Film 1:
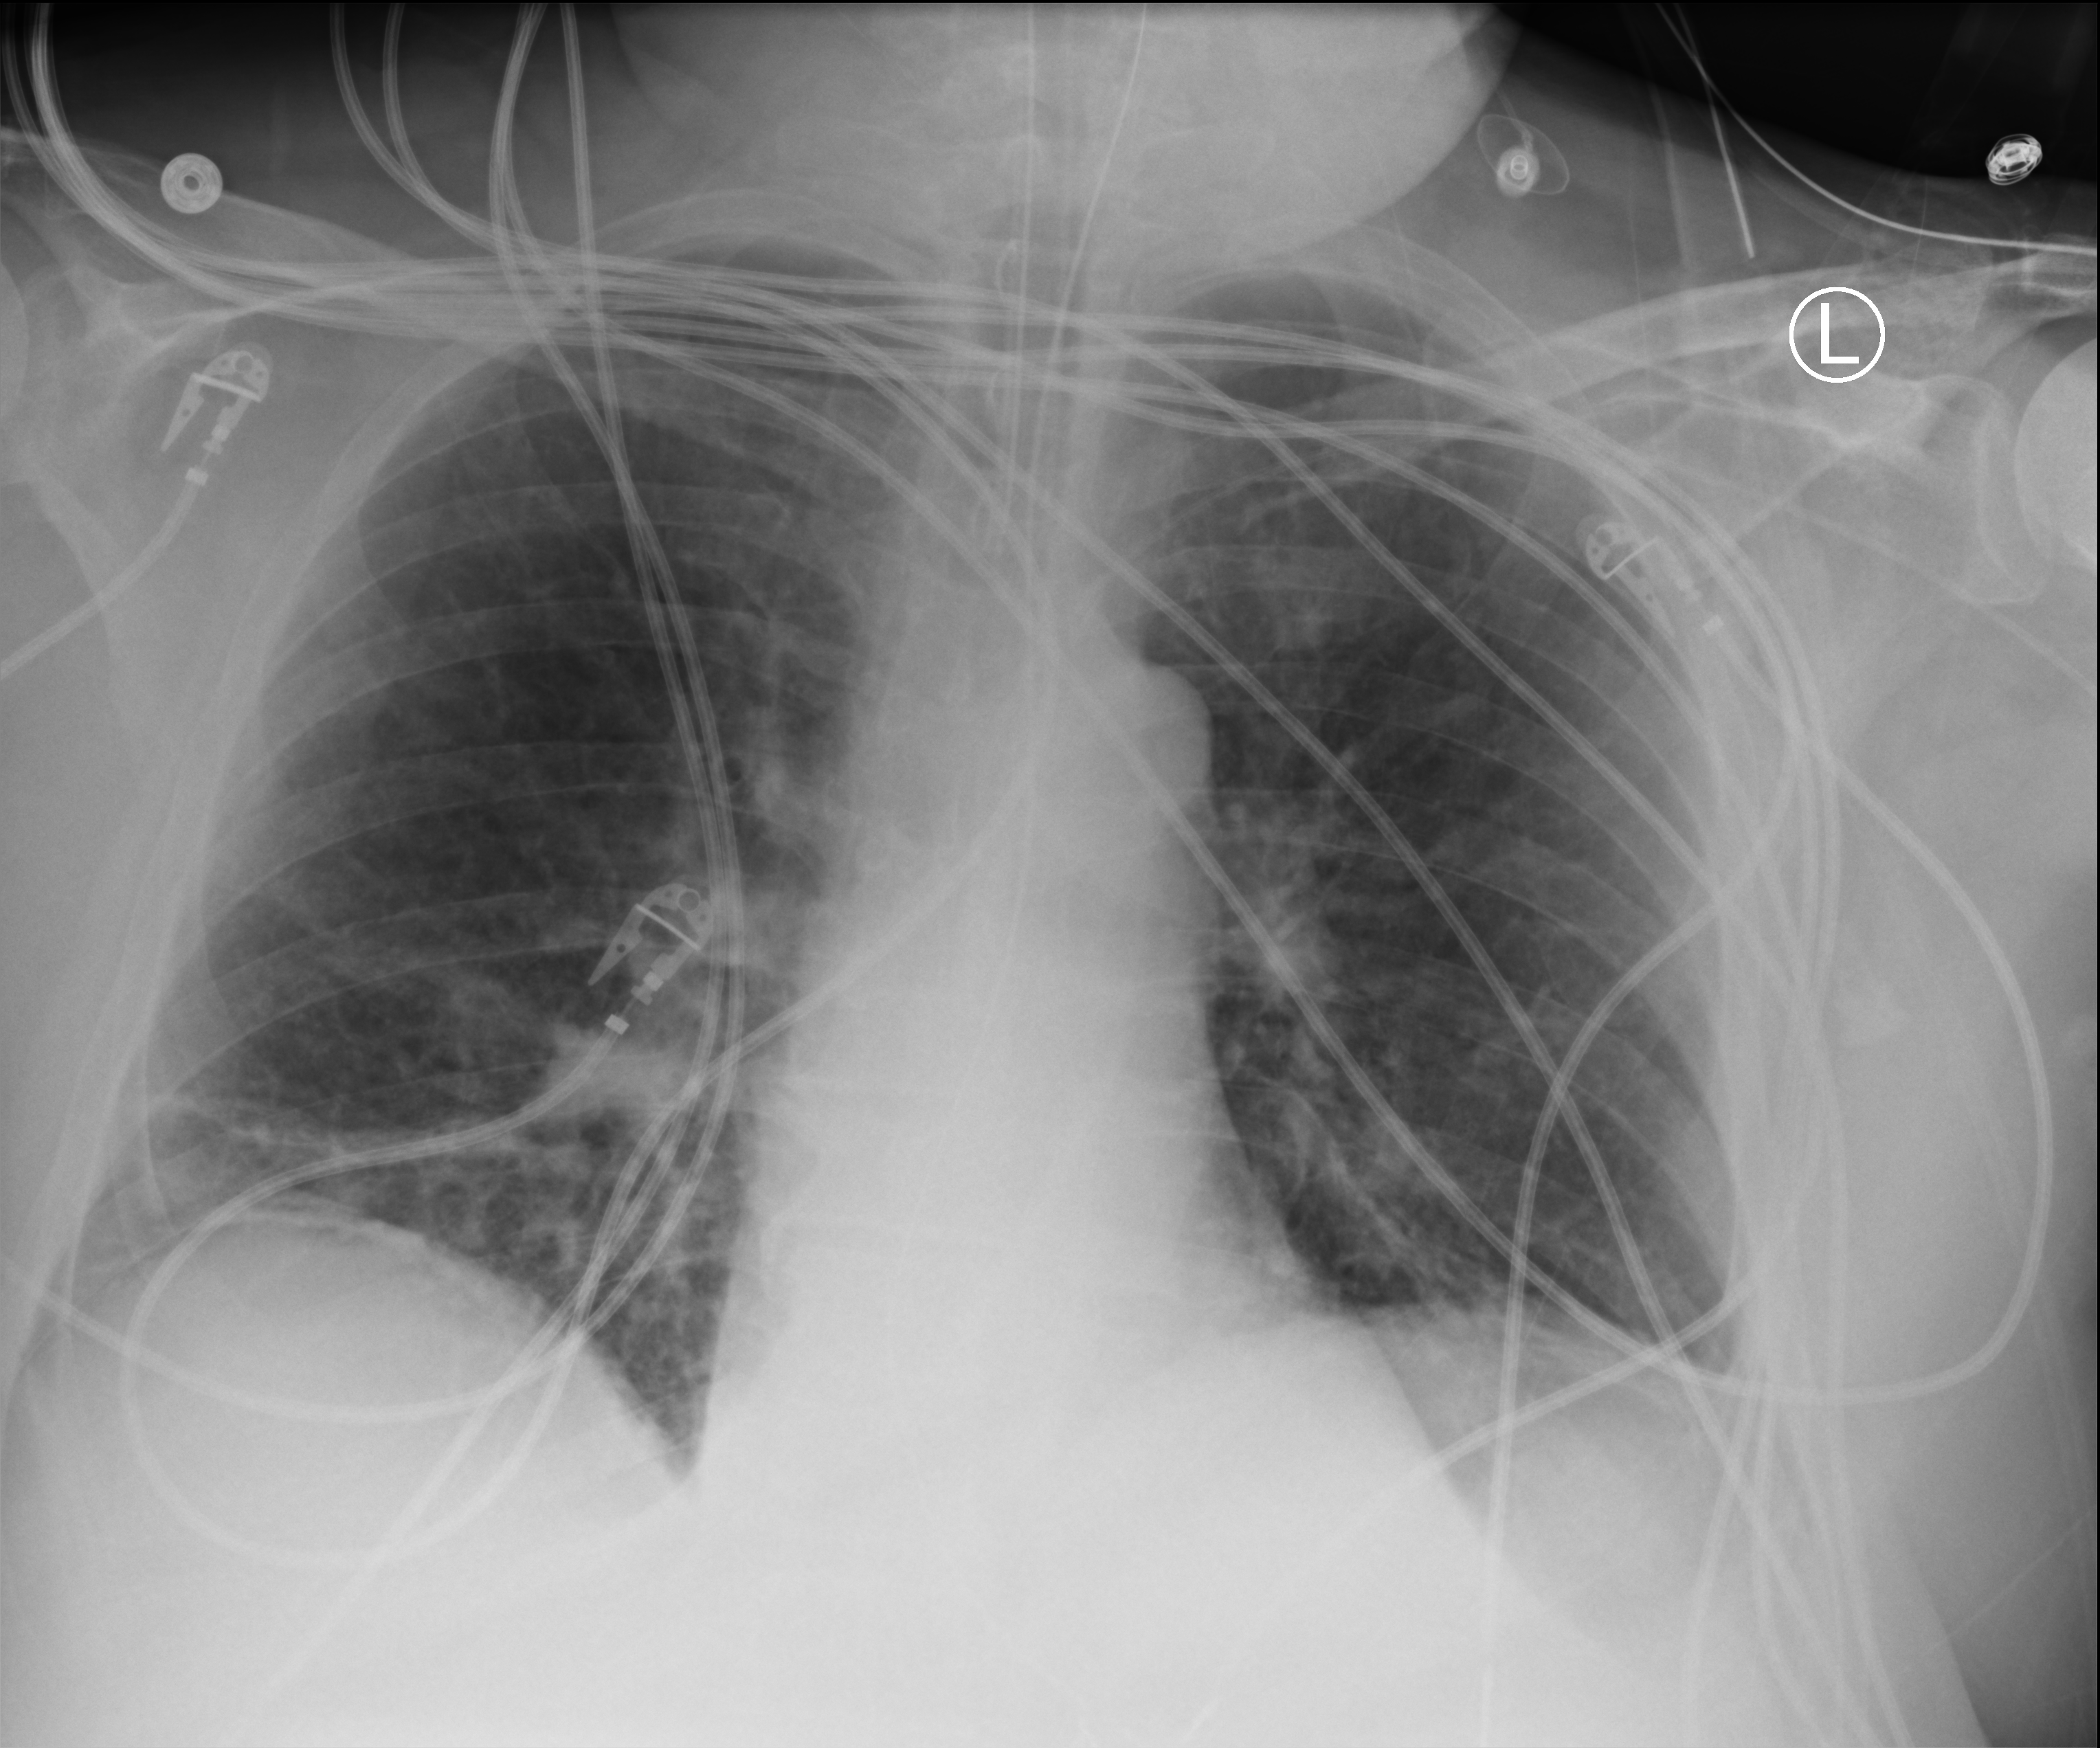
Chest X-ray, frontal view.
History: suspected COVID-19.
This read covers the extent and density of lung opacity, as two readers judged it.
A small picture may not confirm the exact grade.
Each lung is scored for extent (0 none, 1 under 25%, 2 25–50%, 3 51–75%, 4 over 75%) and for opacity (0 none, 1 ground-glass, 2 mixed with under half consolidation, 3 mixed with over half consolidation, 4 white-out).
Reader 1: extent right 1, left 0 (total 1); opacity right 1, left 0 (total 1).
Reader 2: extent right 1, left 1 (total 2); opacity right 1, left 2 (total 3).
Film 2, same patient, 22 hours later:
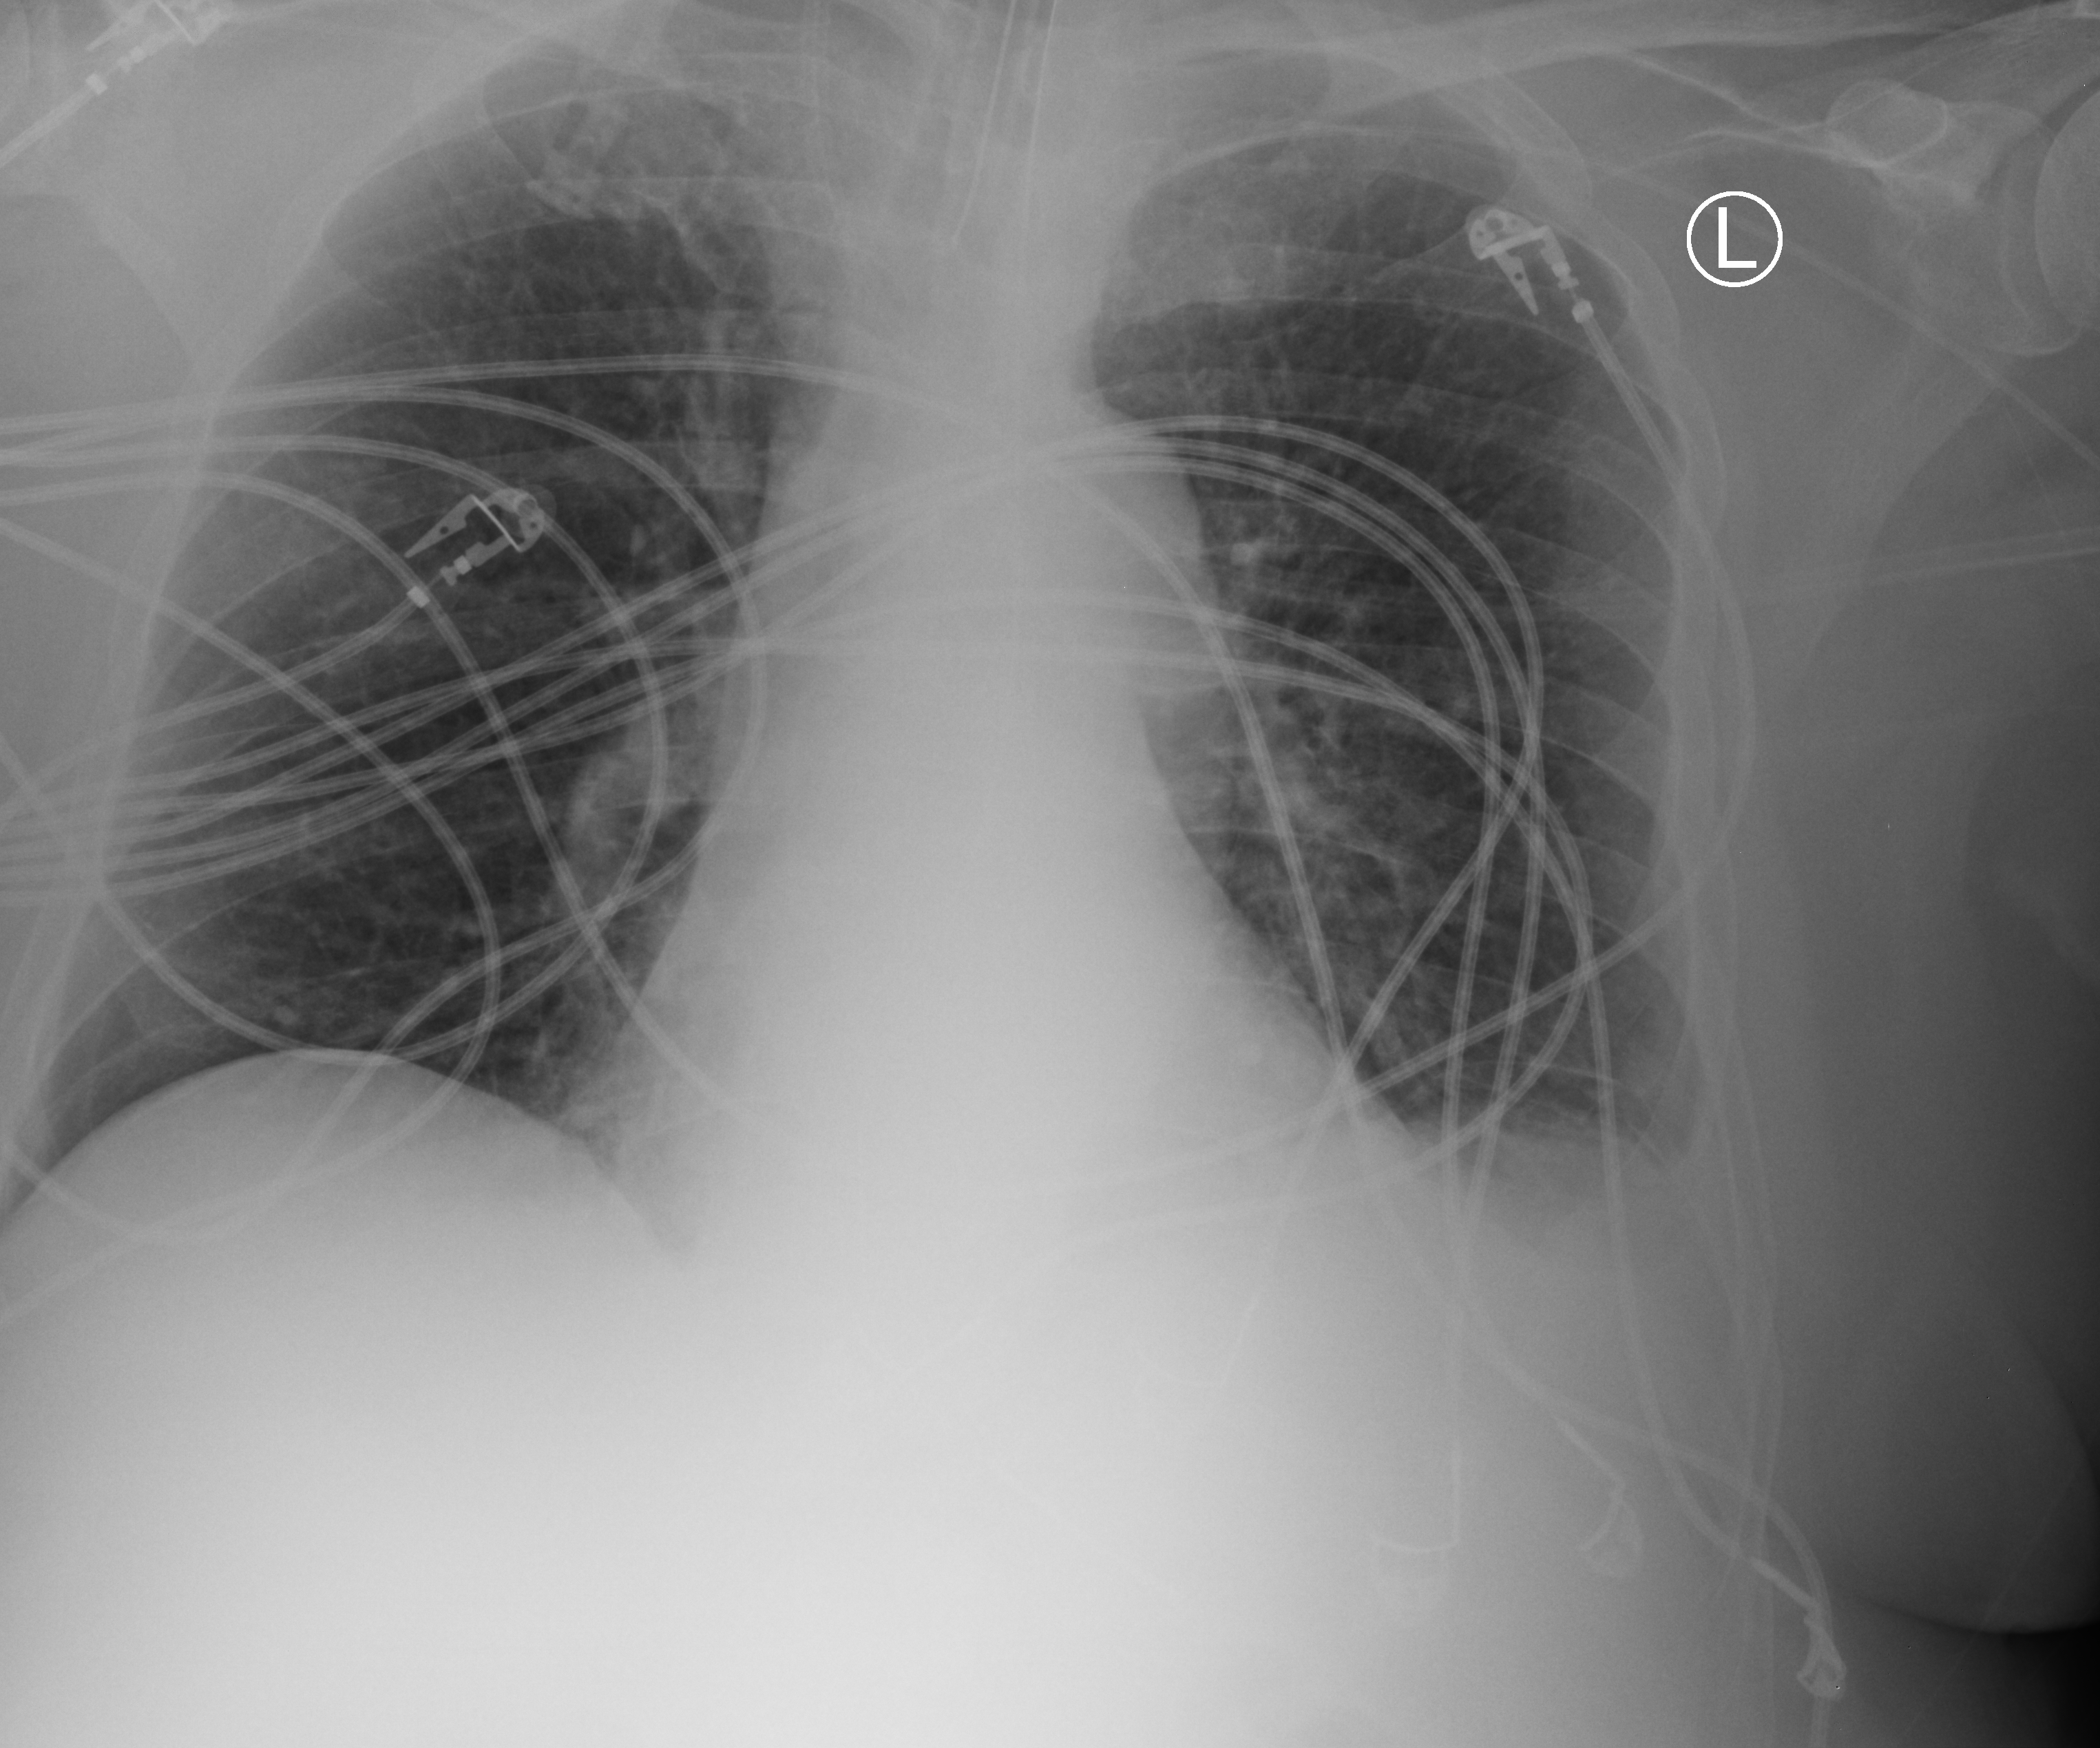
Reader 1: extent right 0, left 1 (total 1); opacity right 0, left 0 (total 0).
Reader 2: extent right 0, left 1 (total 1); opacity right 0, left 2 (total 2).
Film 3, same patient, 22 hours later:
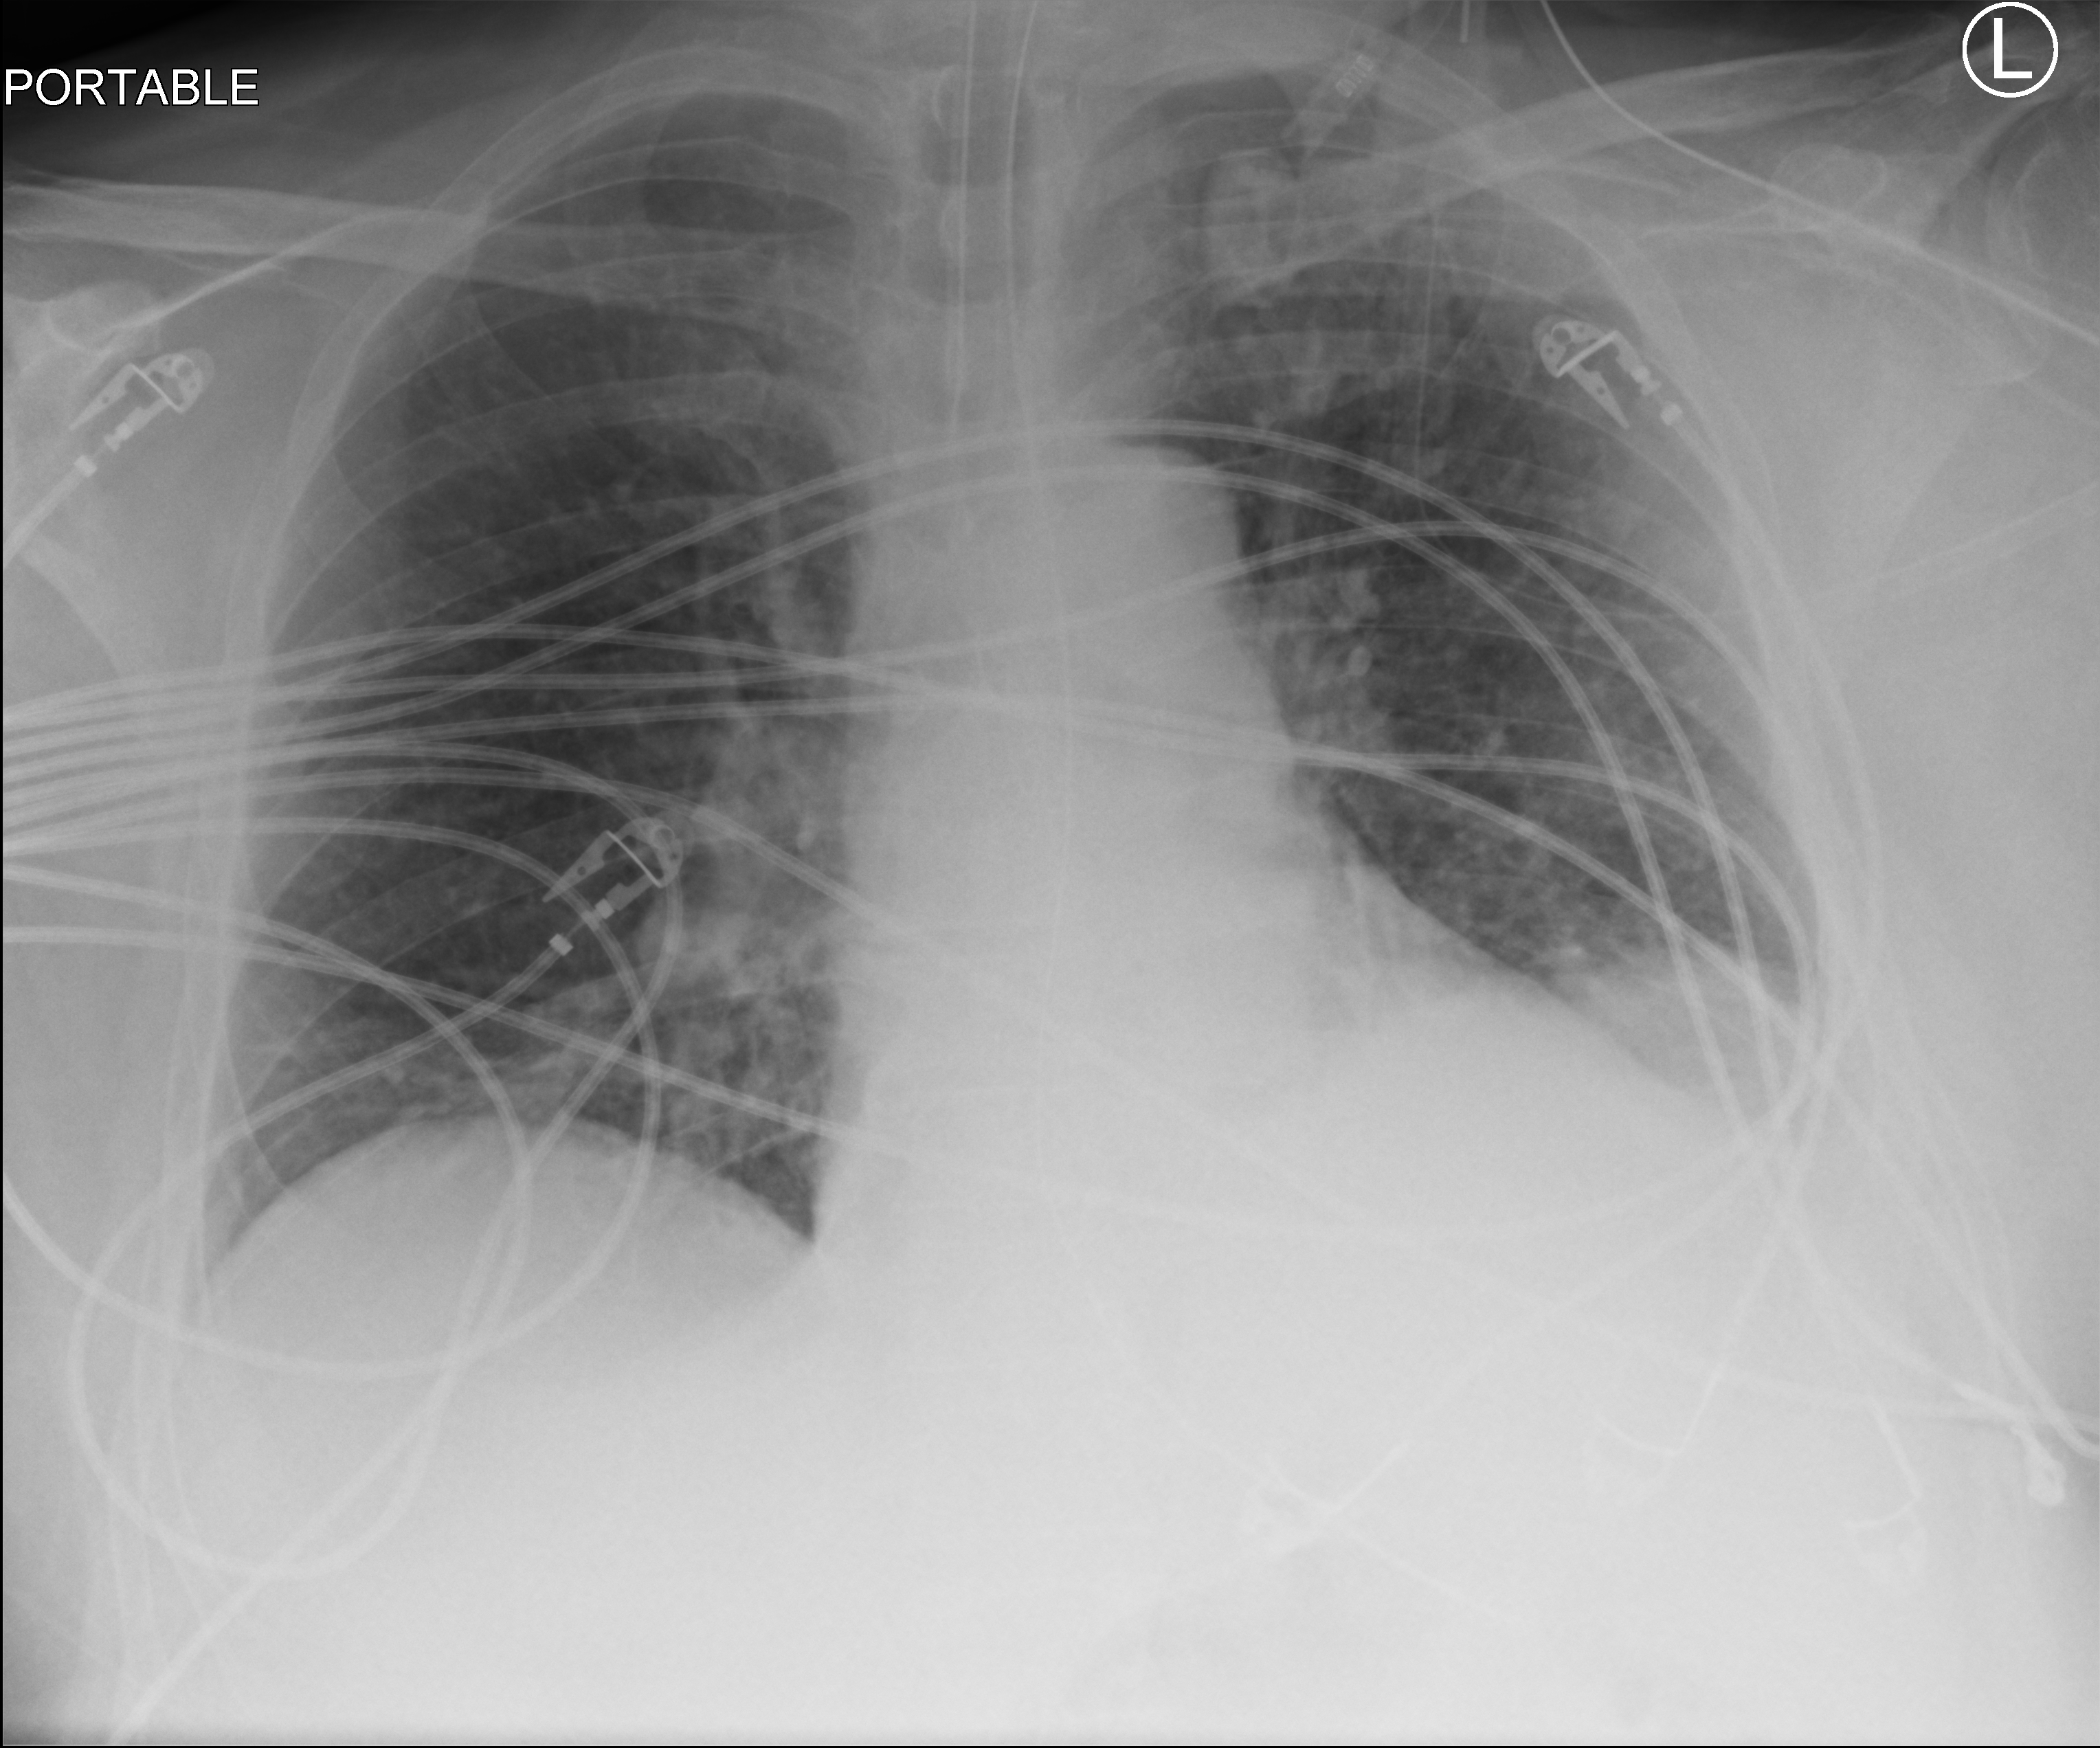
Reader 1: extent right 1, left 1 (total 2); opacity right 1, left 1 (total 2).
Reader 2: extent right 0, left 1 (total 1); opacity right 0, left 2 (total 2).
The first and last films have the same mean total extent, 1.5 of 8.